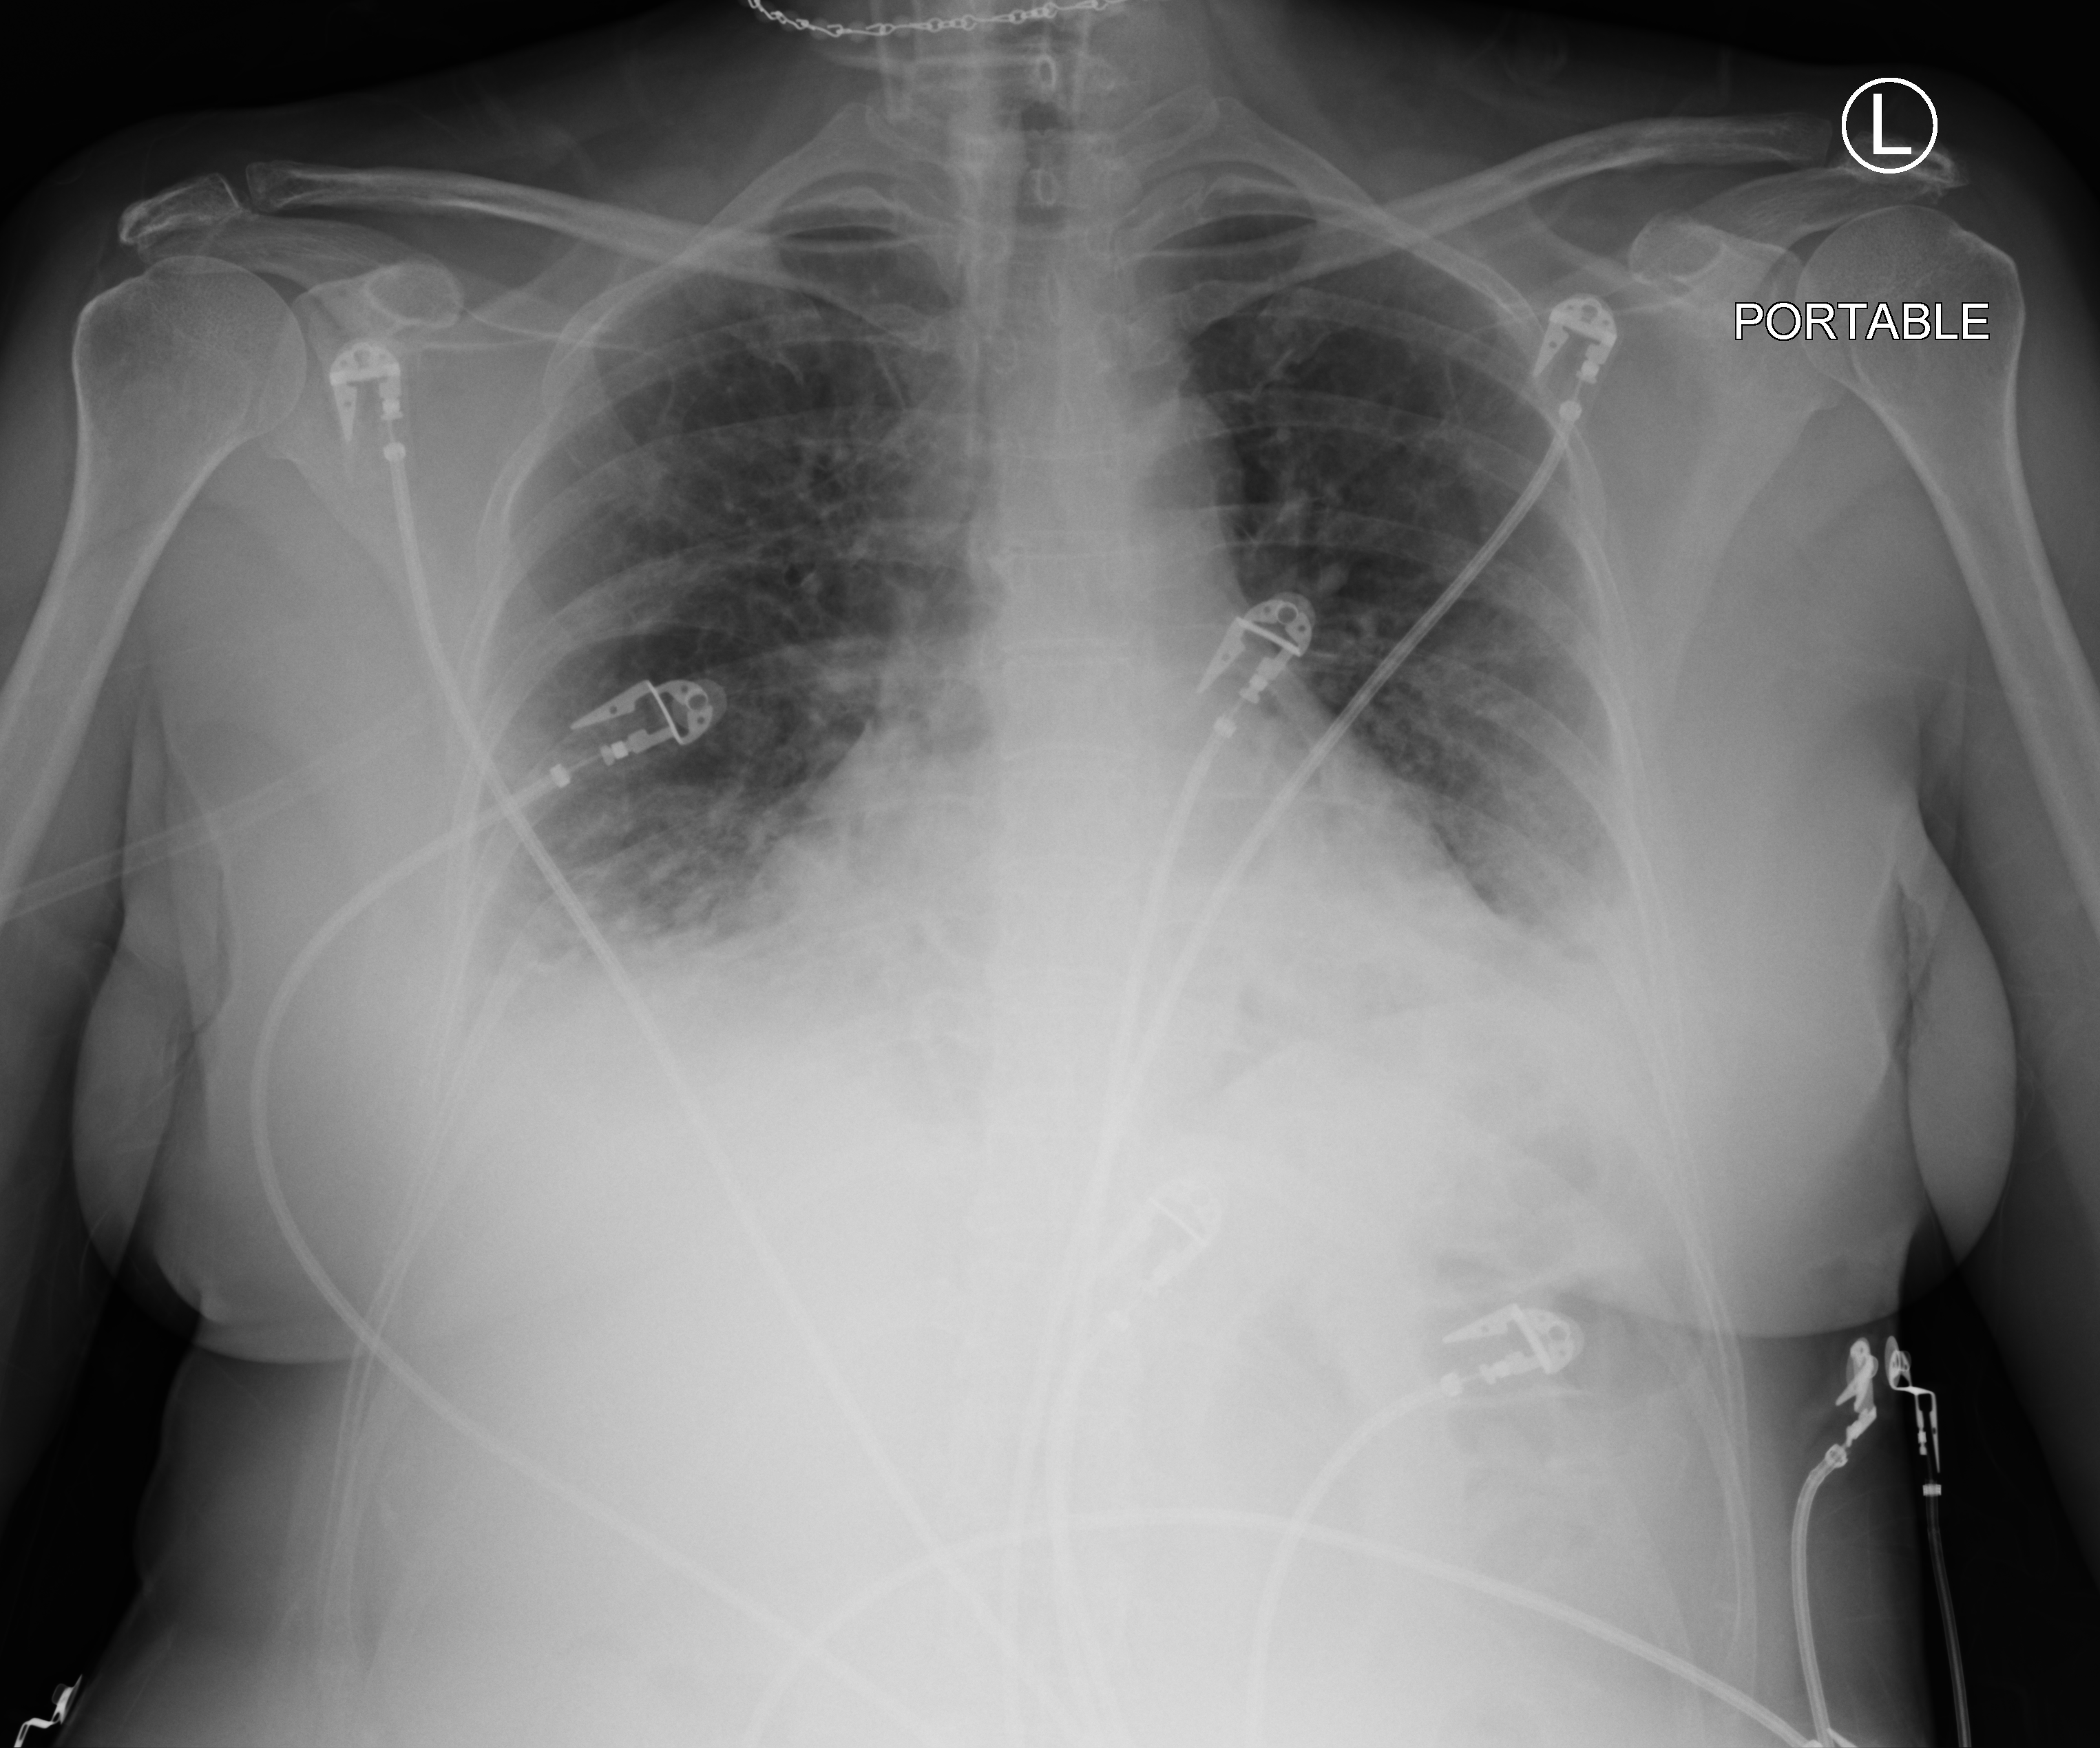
Frontal chest film.
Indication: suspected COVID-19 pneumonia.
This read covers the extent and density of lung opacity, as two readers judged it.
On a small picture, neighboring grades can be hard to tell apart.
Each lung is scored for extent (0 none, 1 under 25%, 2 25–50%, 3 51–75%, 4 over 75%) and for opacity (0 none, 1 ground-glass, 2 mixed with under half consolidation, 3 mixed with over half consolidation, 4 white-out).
Reader 1: extent right 1, left 2 (total 3); opacity right 2, left 2 (total 4).
Reader 2: extent right 1, left 2 (total 3); opacity right 2, left 3 (total 5).
Note: bibasilar pneumonia.